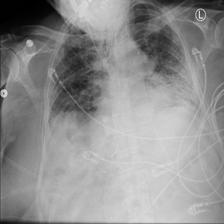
Frontal chest radiograph.
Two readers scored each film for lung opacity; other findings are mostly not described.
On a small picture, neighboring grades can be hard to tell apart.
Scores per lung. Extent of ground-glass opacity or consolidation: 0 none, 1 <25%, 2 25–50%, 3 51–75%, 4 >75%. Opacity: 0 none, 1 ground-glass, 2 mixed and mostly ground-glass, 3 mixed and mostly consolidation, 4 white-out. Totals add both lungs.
Reader 1: extent right 3, left 3 (total 6); opacity right 1, left 3 (total 4).
Reader 2: extent right 3, left 2 (total 5); opacity right 1, left 3 (total 4).